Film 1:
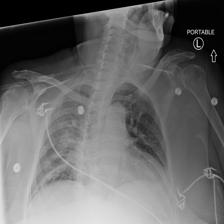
Frontal chest film.
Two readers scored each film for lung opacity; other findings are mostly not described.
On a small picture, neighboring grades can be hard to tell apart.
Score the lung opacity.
Right lung: one reader saw mixed opacity, mostly ground-glass, involving over 75%; the other saw mixed opacity, mostly consolidation, involving 51–75%. Left lung: one reader saw mixed opacity, mostly ground-glass, involving under 25%; the other saw ground-glass opacity, involving under 25%.
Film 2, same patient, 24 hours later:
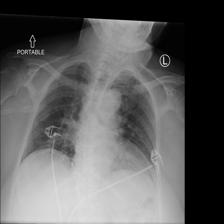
Right lung: one reader saw mixed opacity, mostly ground-glass, involving under 25%; the other saw mixed opacity, mostly consolidation, involving 51–75%. Left lung: one reader saw mixed opacity, mostly ground-glass, involving under 25%; the other saw ground-glass opacity, involving under 25%.
Mean total extent fell from 4.5 of 8 on the first film to 3 on the last.